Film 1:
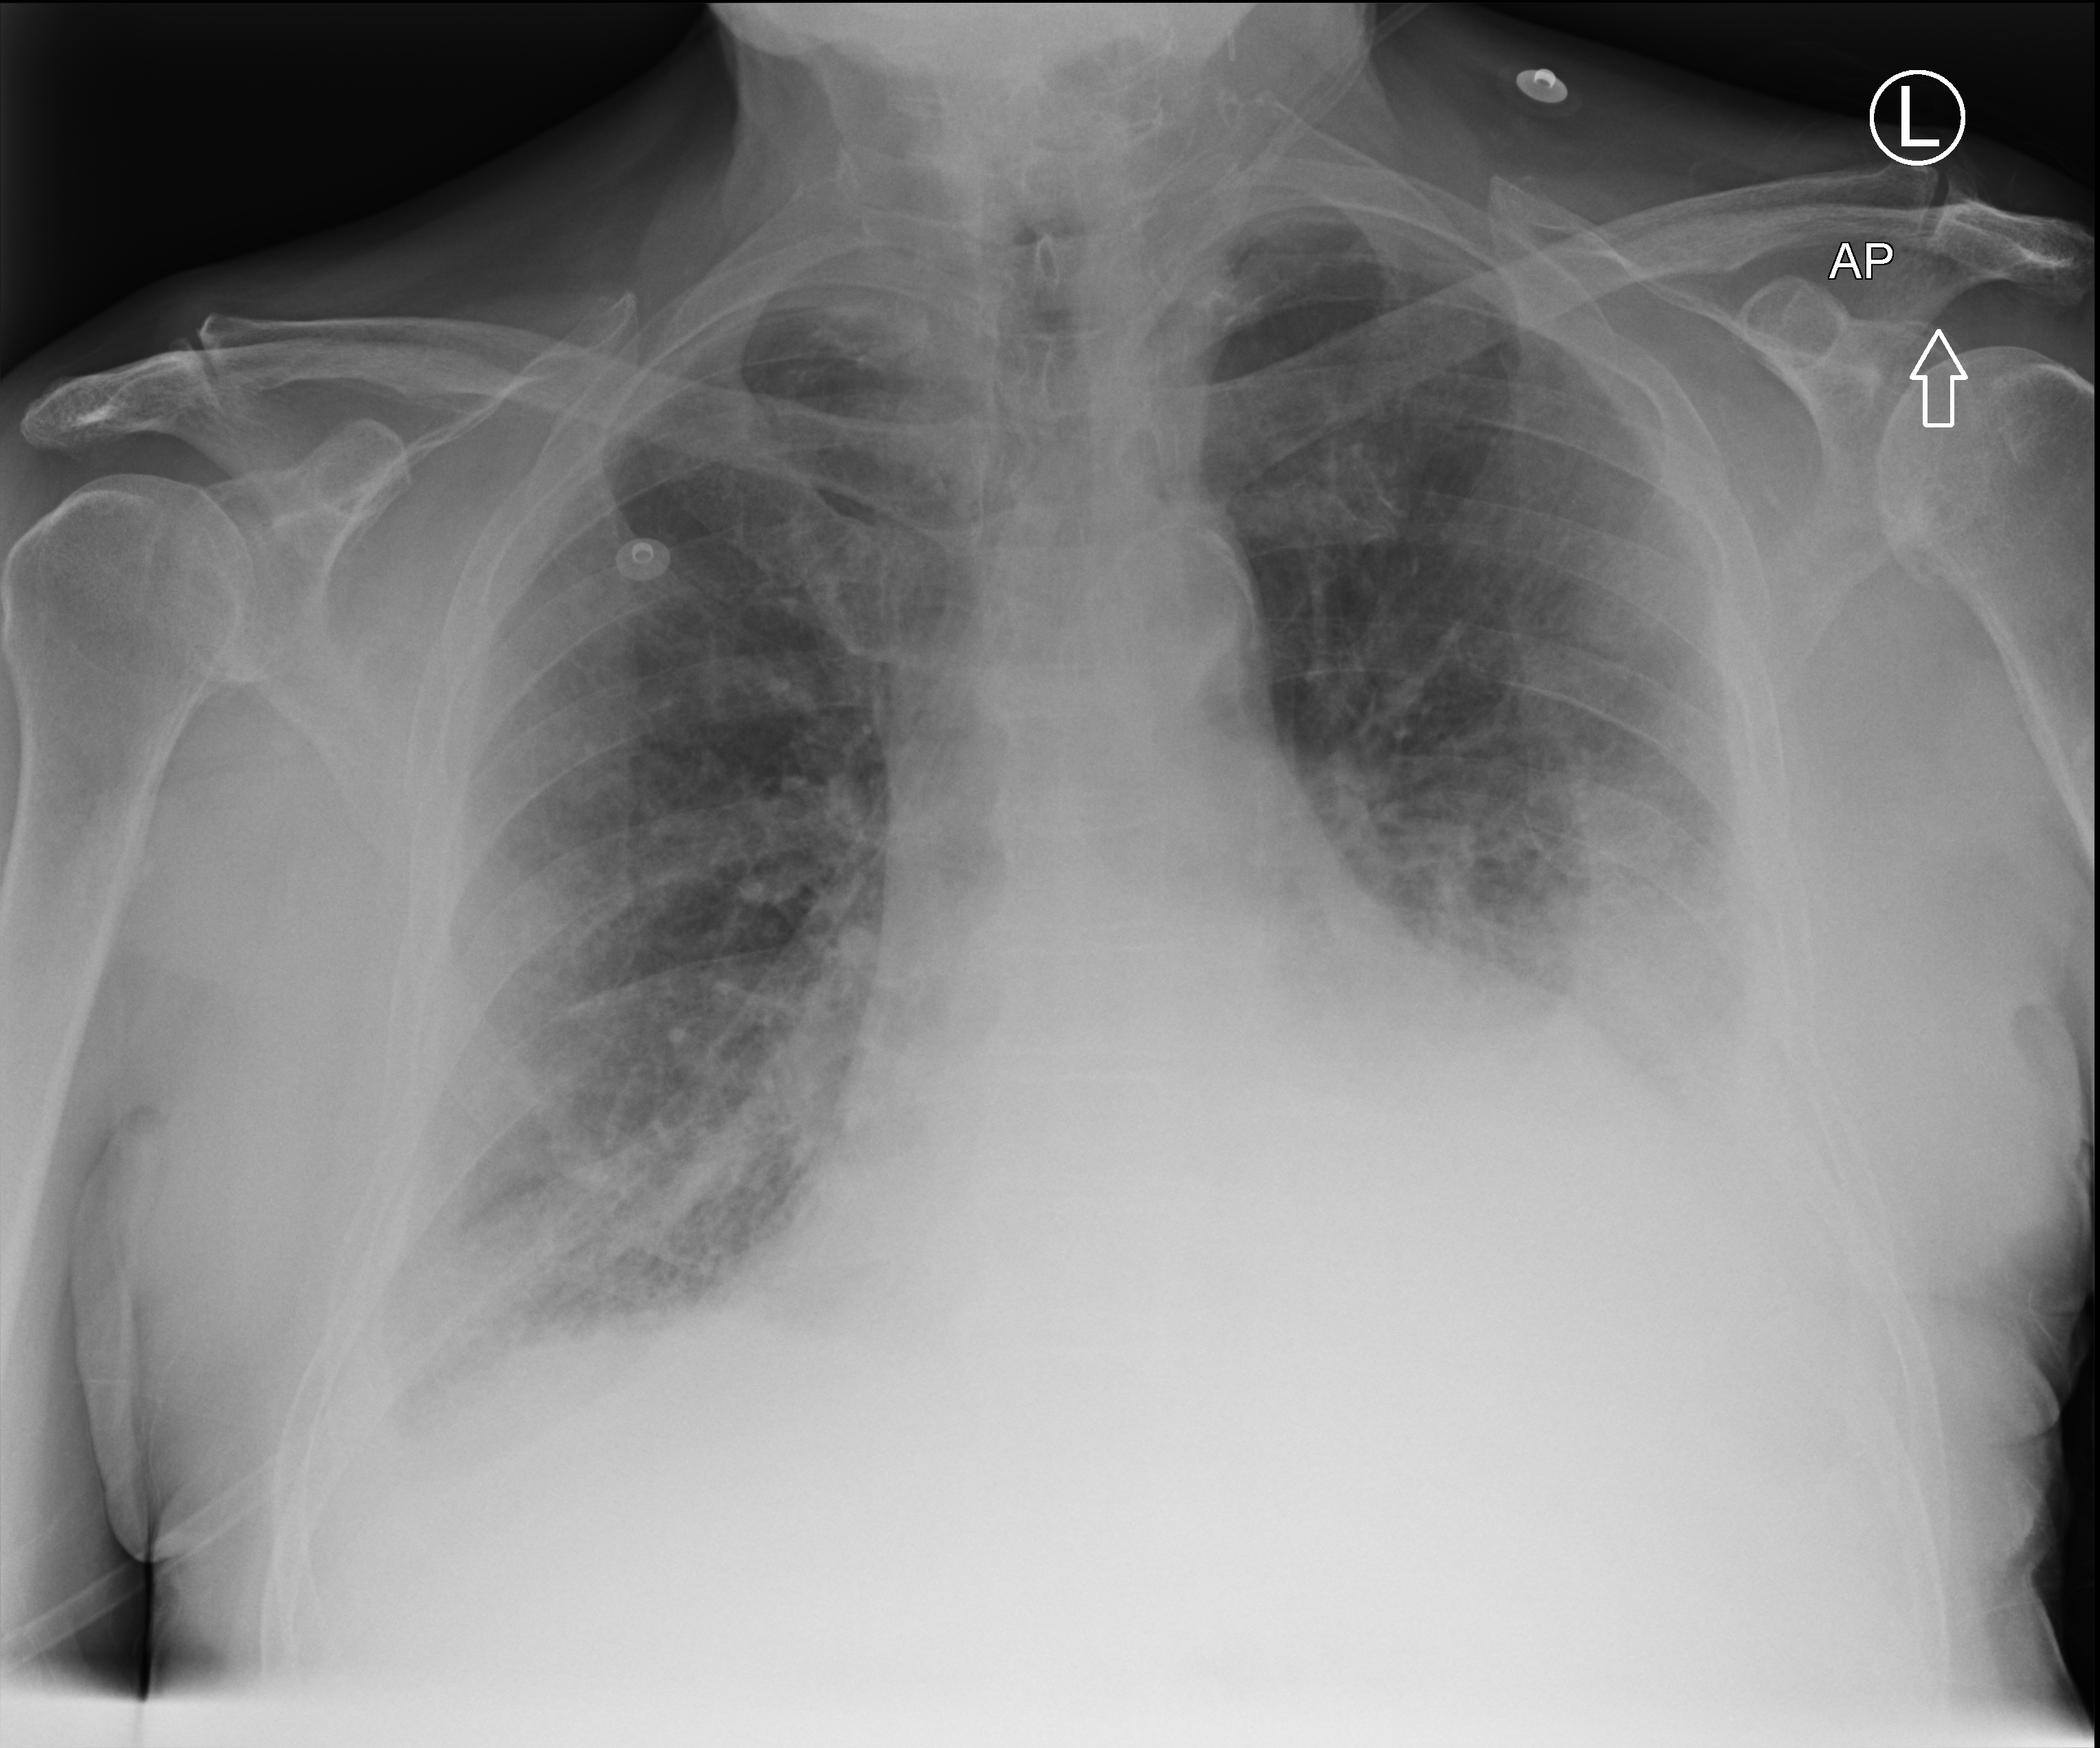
Frontal chest radiograph.
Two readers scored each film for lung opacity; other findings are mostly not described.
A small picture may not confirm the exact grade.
Right lung: one reader saw ground-glass opacity, involving under 25%; the other saw mixed opacity, mostly ground-glass, involving 25–50%. Left lung: mixed opacity, mostly consolidation, involving 25–75% (readers differ).
Note: bilateral pleural effusions.
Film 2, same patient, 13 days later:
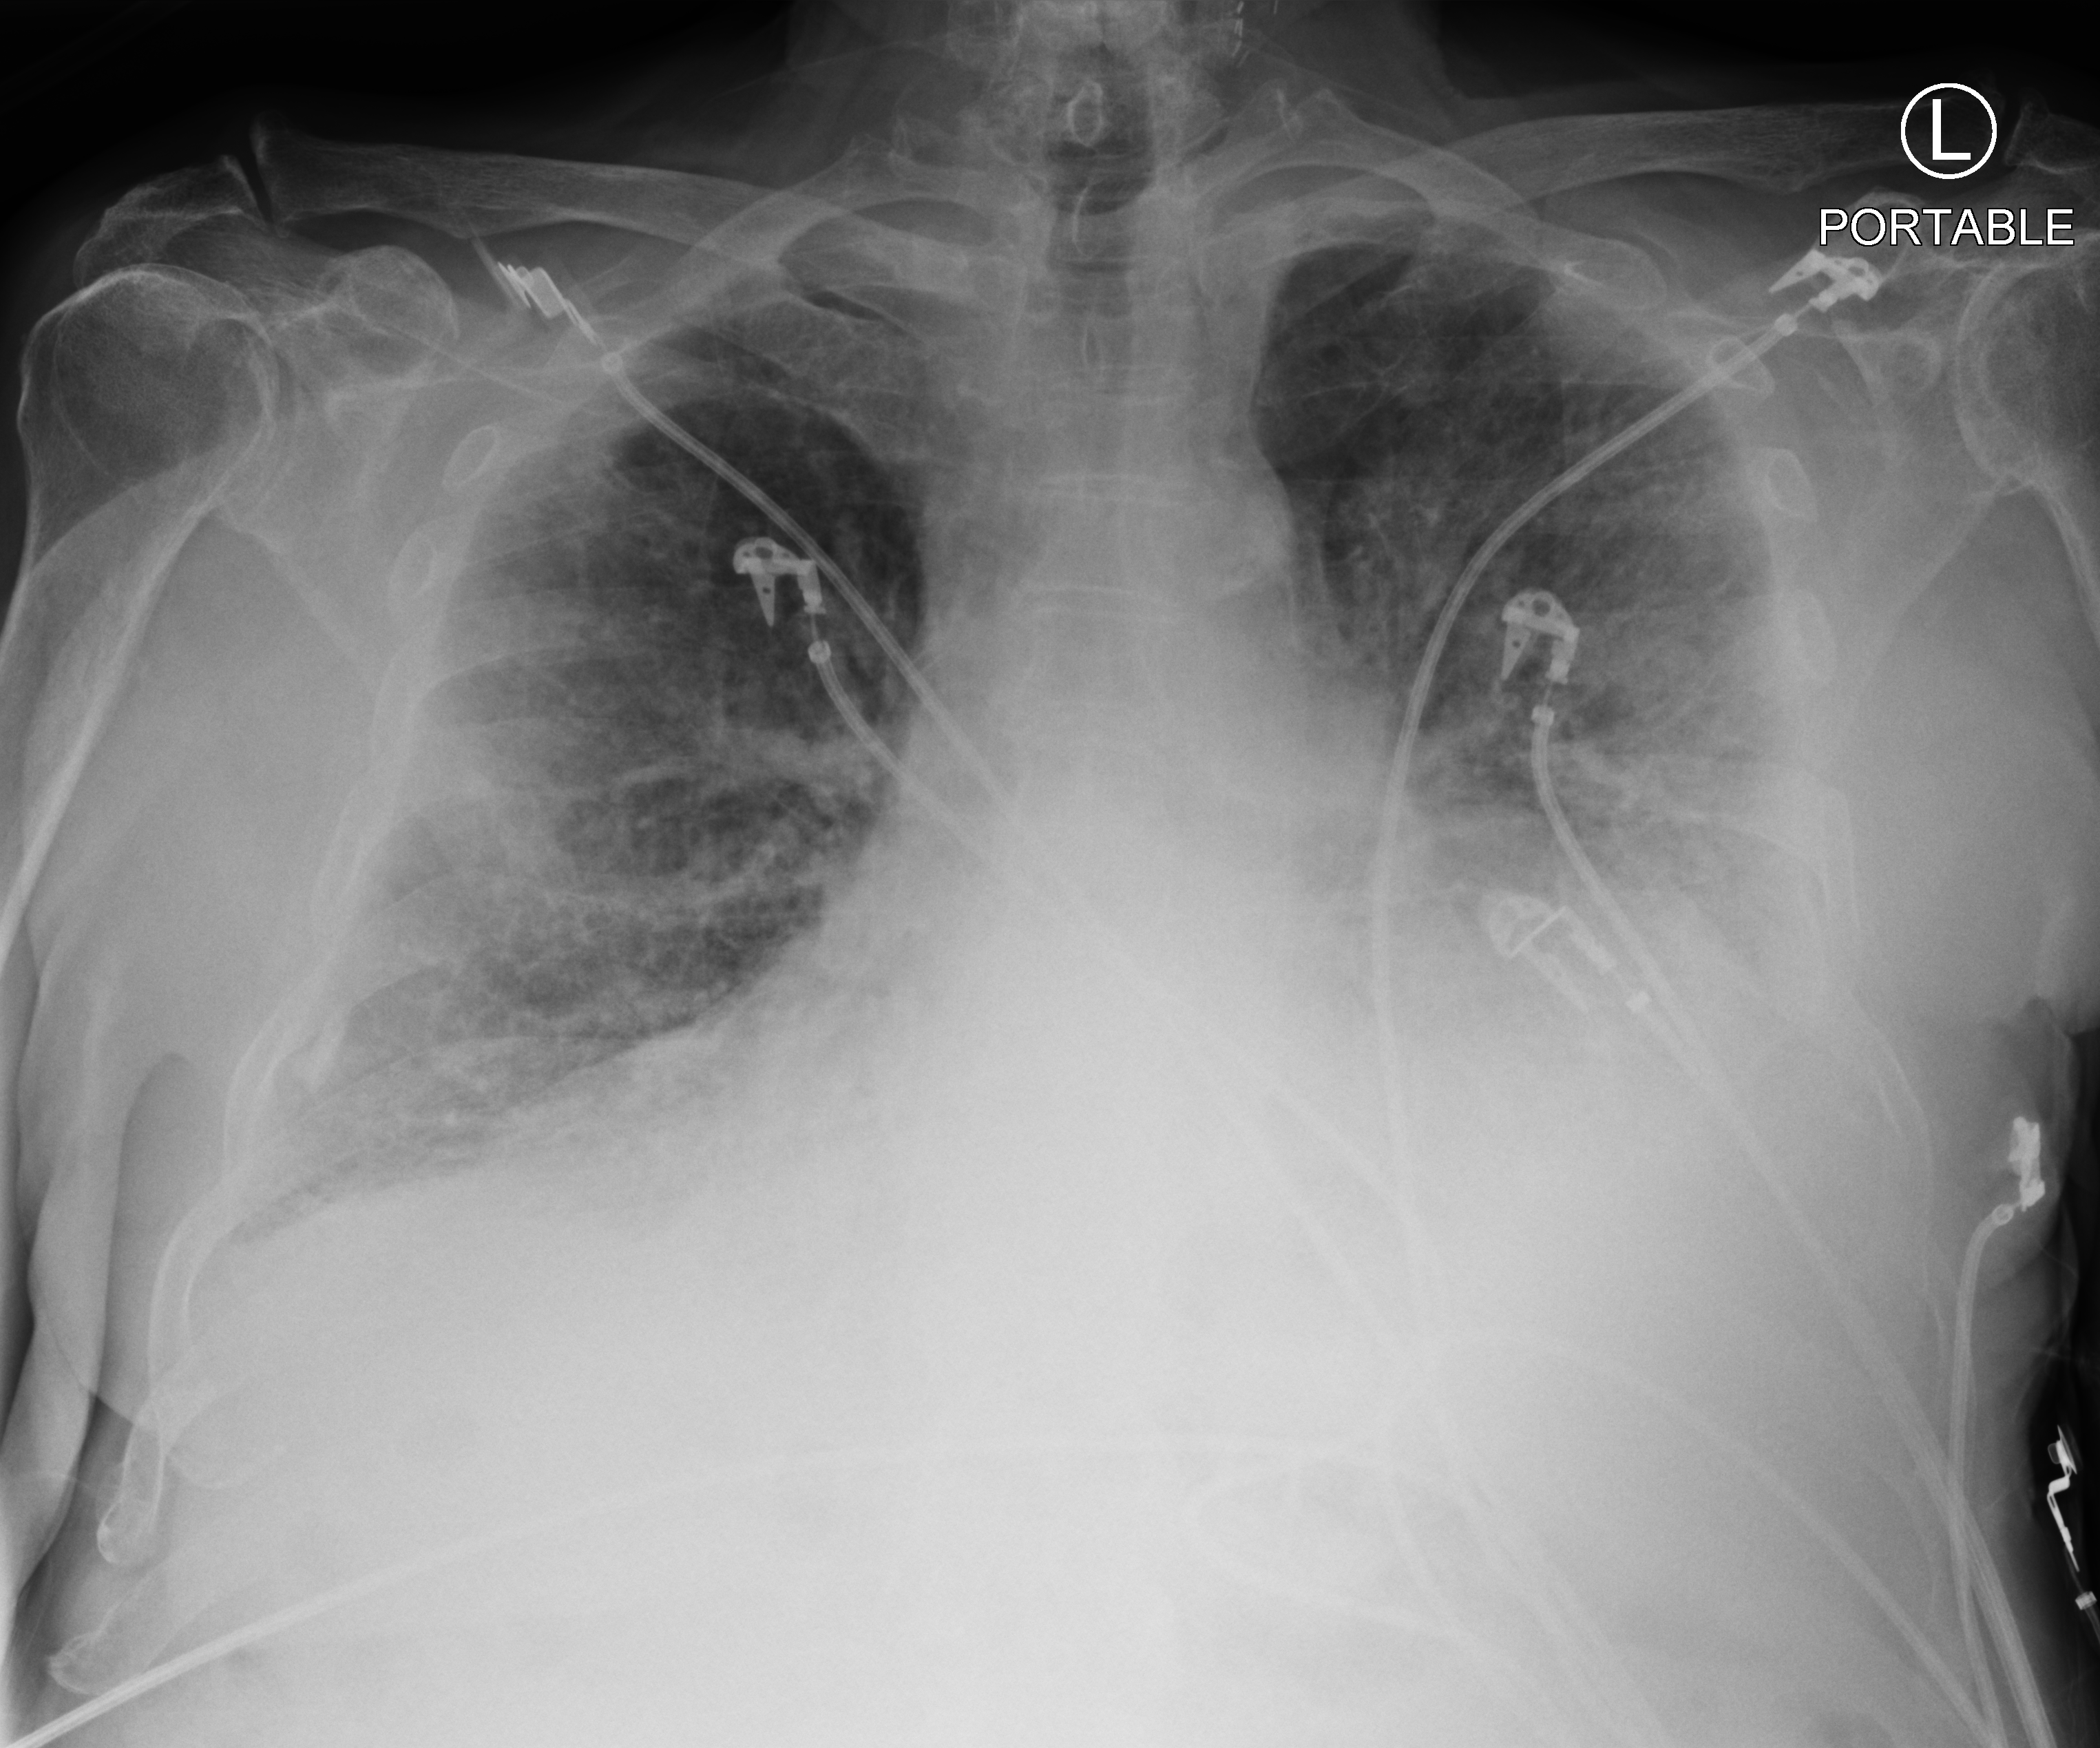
Right lung: mixed opacity, mostly ground-glass, involving 51–75%. Left lung: mixed opacity, mostly consolidation, involving 51–100% (readers differ).
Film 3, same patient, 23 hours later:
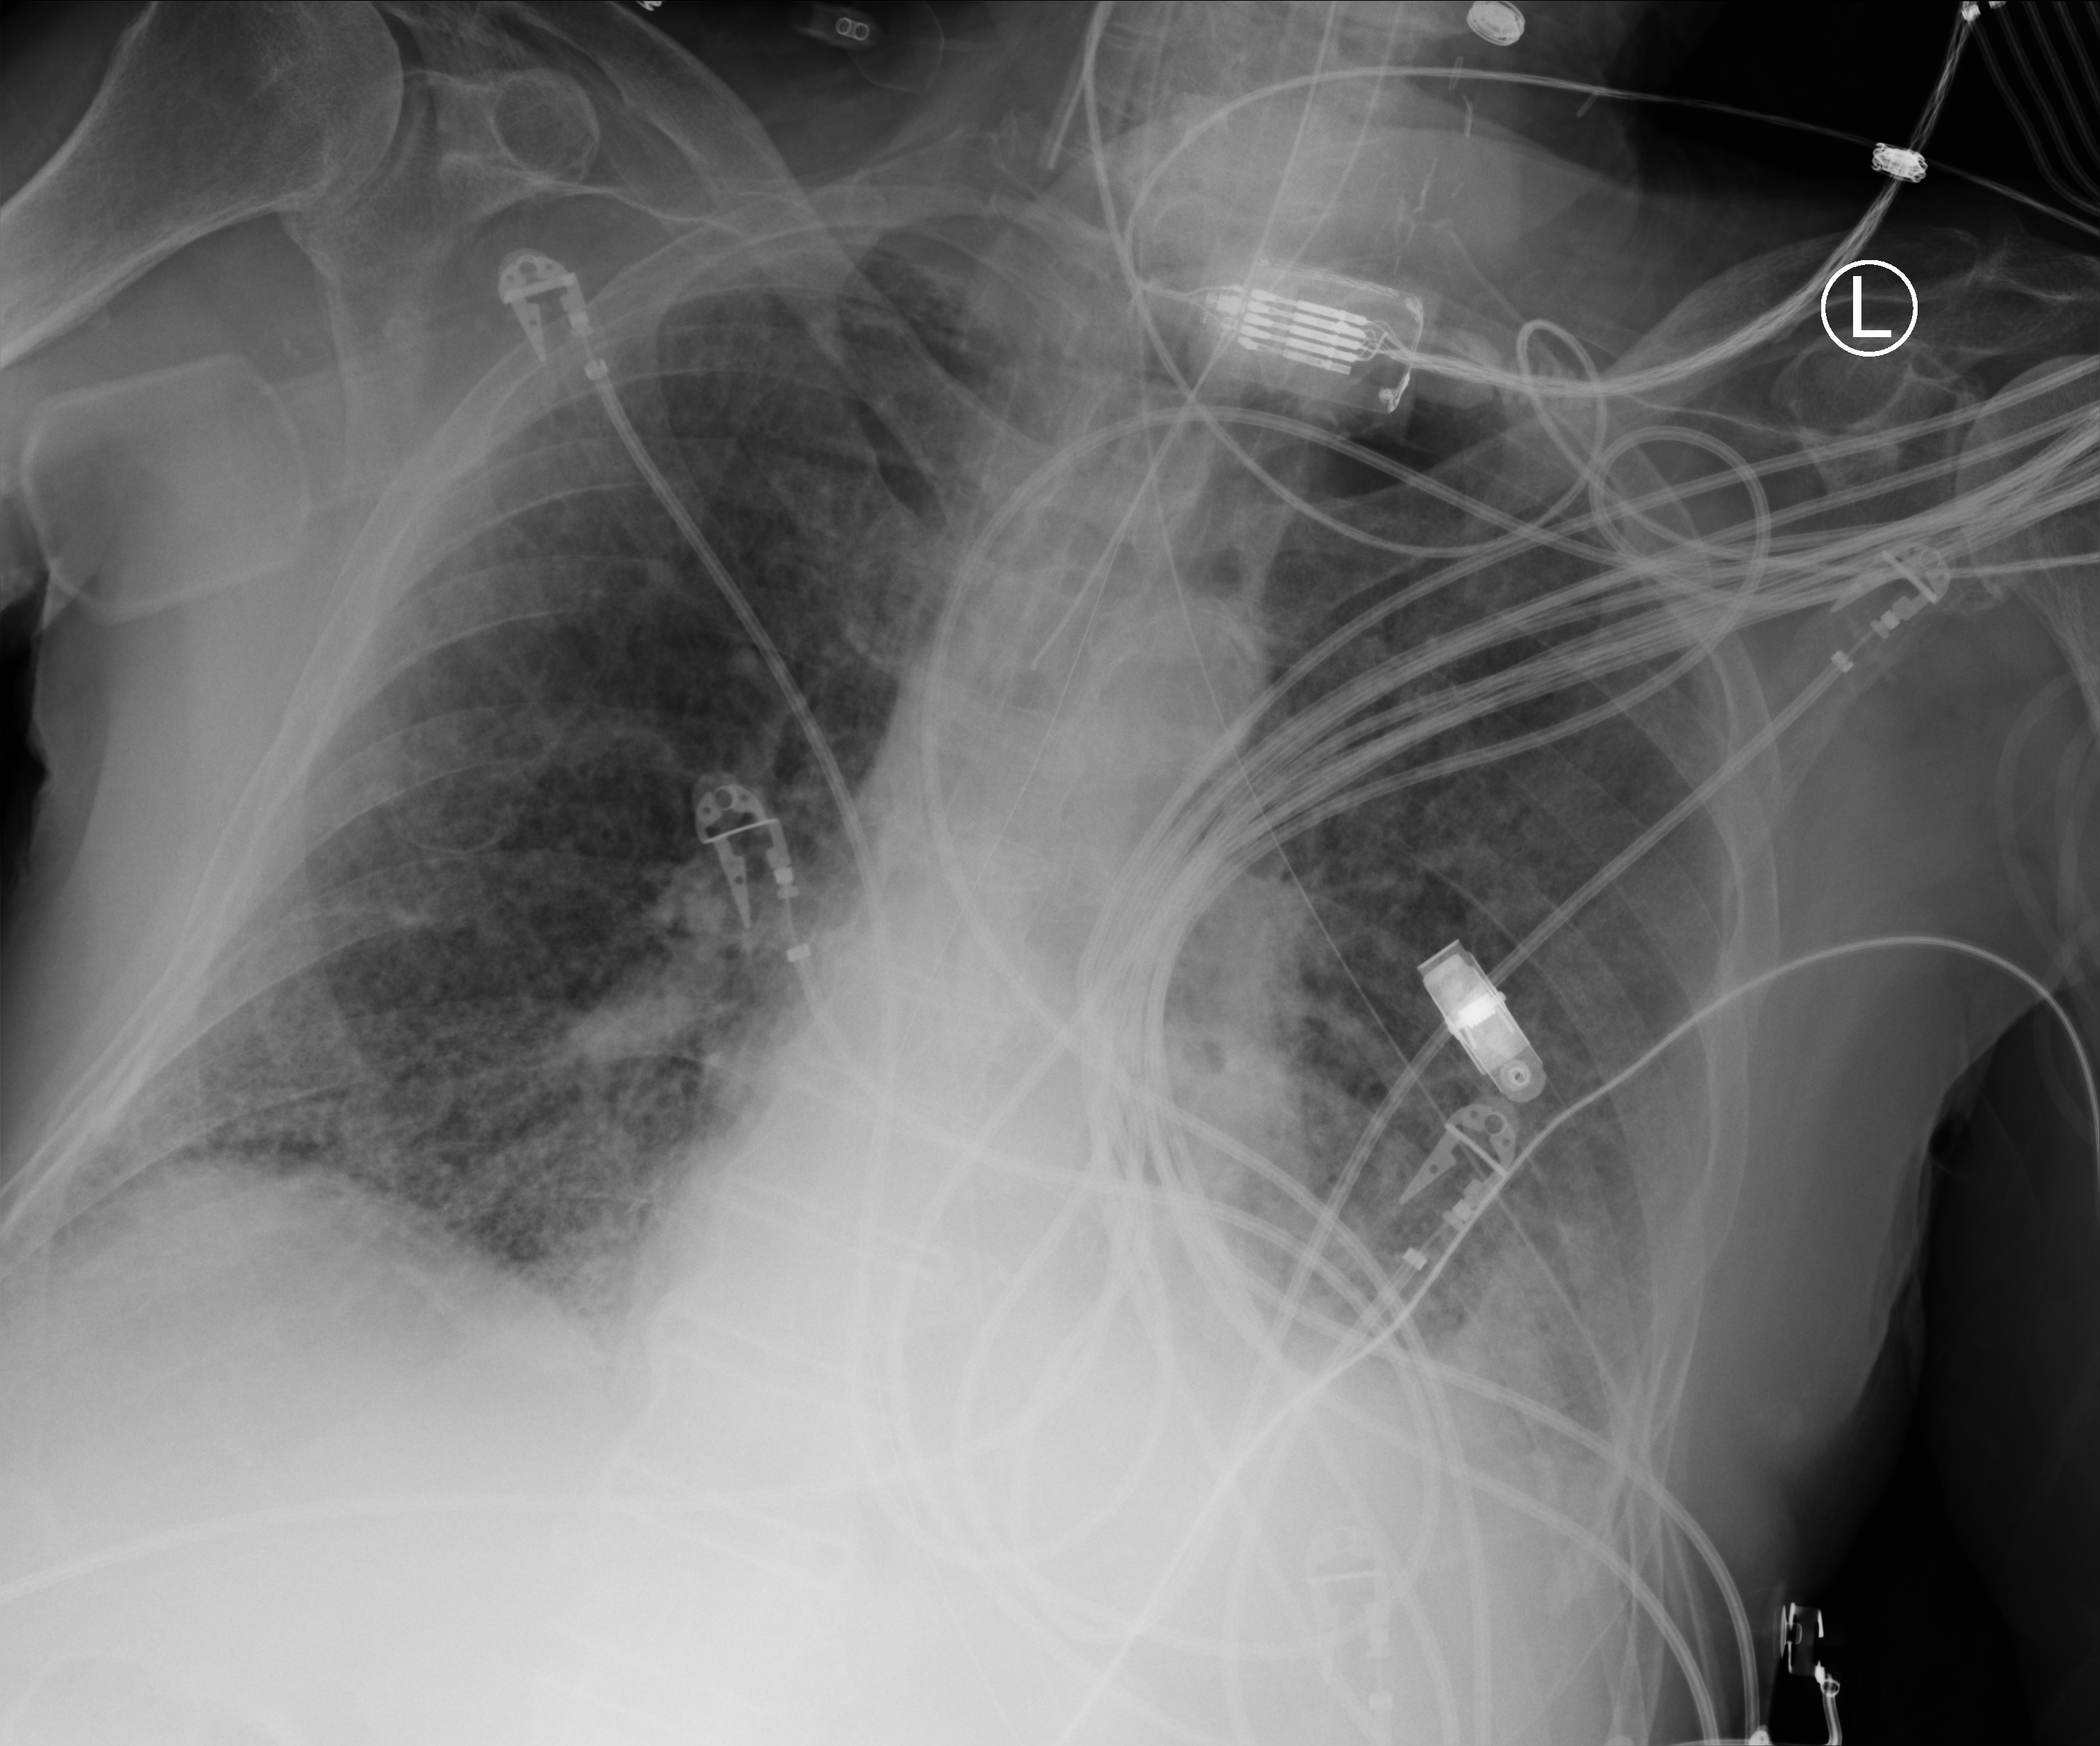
Right lung: one reader saw ground-glass opacity, involving 51–75%; the other saw mixed opacity, mostly ground-glass, involving 25–50%. Left lung: mixed opacity, mostly ground-glass, involving 25–75% (readers differ).
Mean total extent rose from 4 of 8 on the first film to 5 on the last.